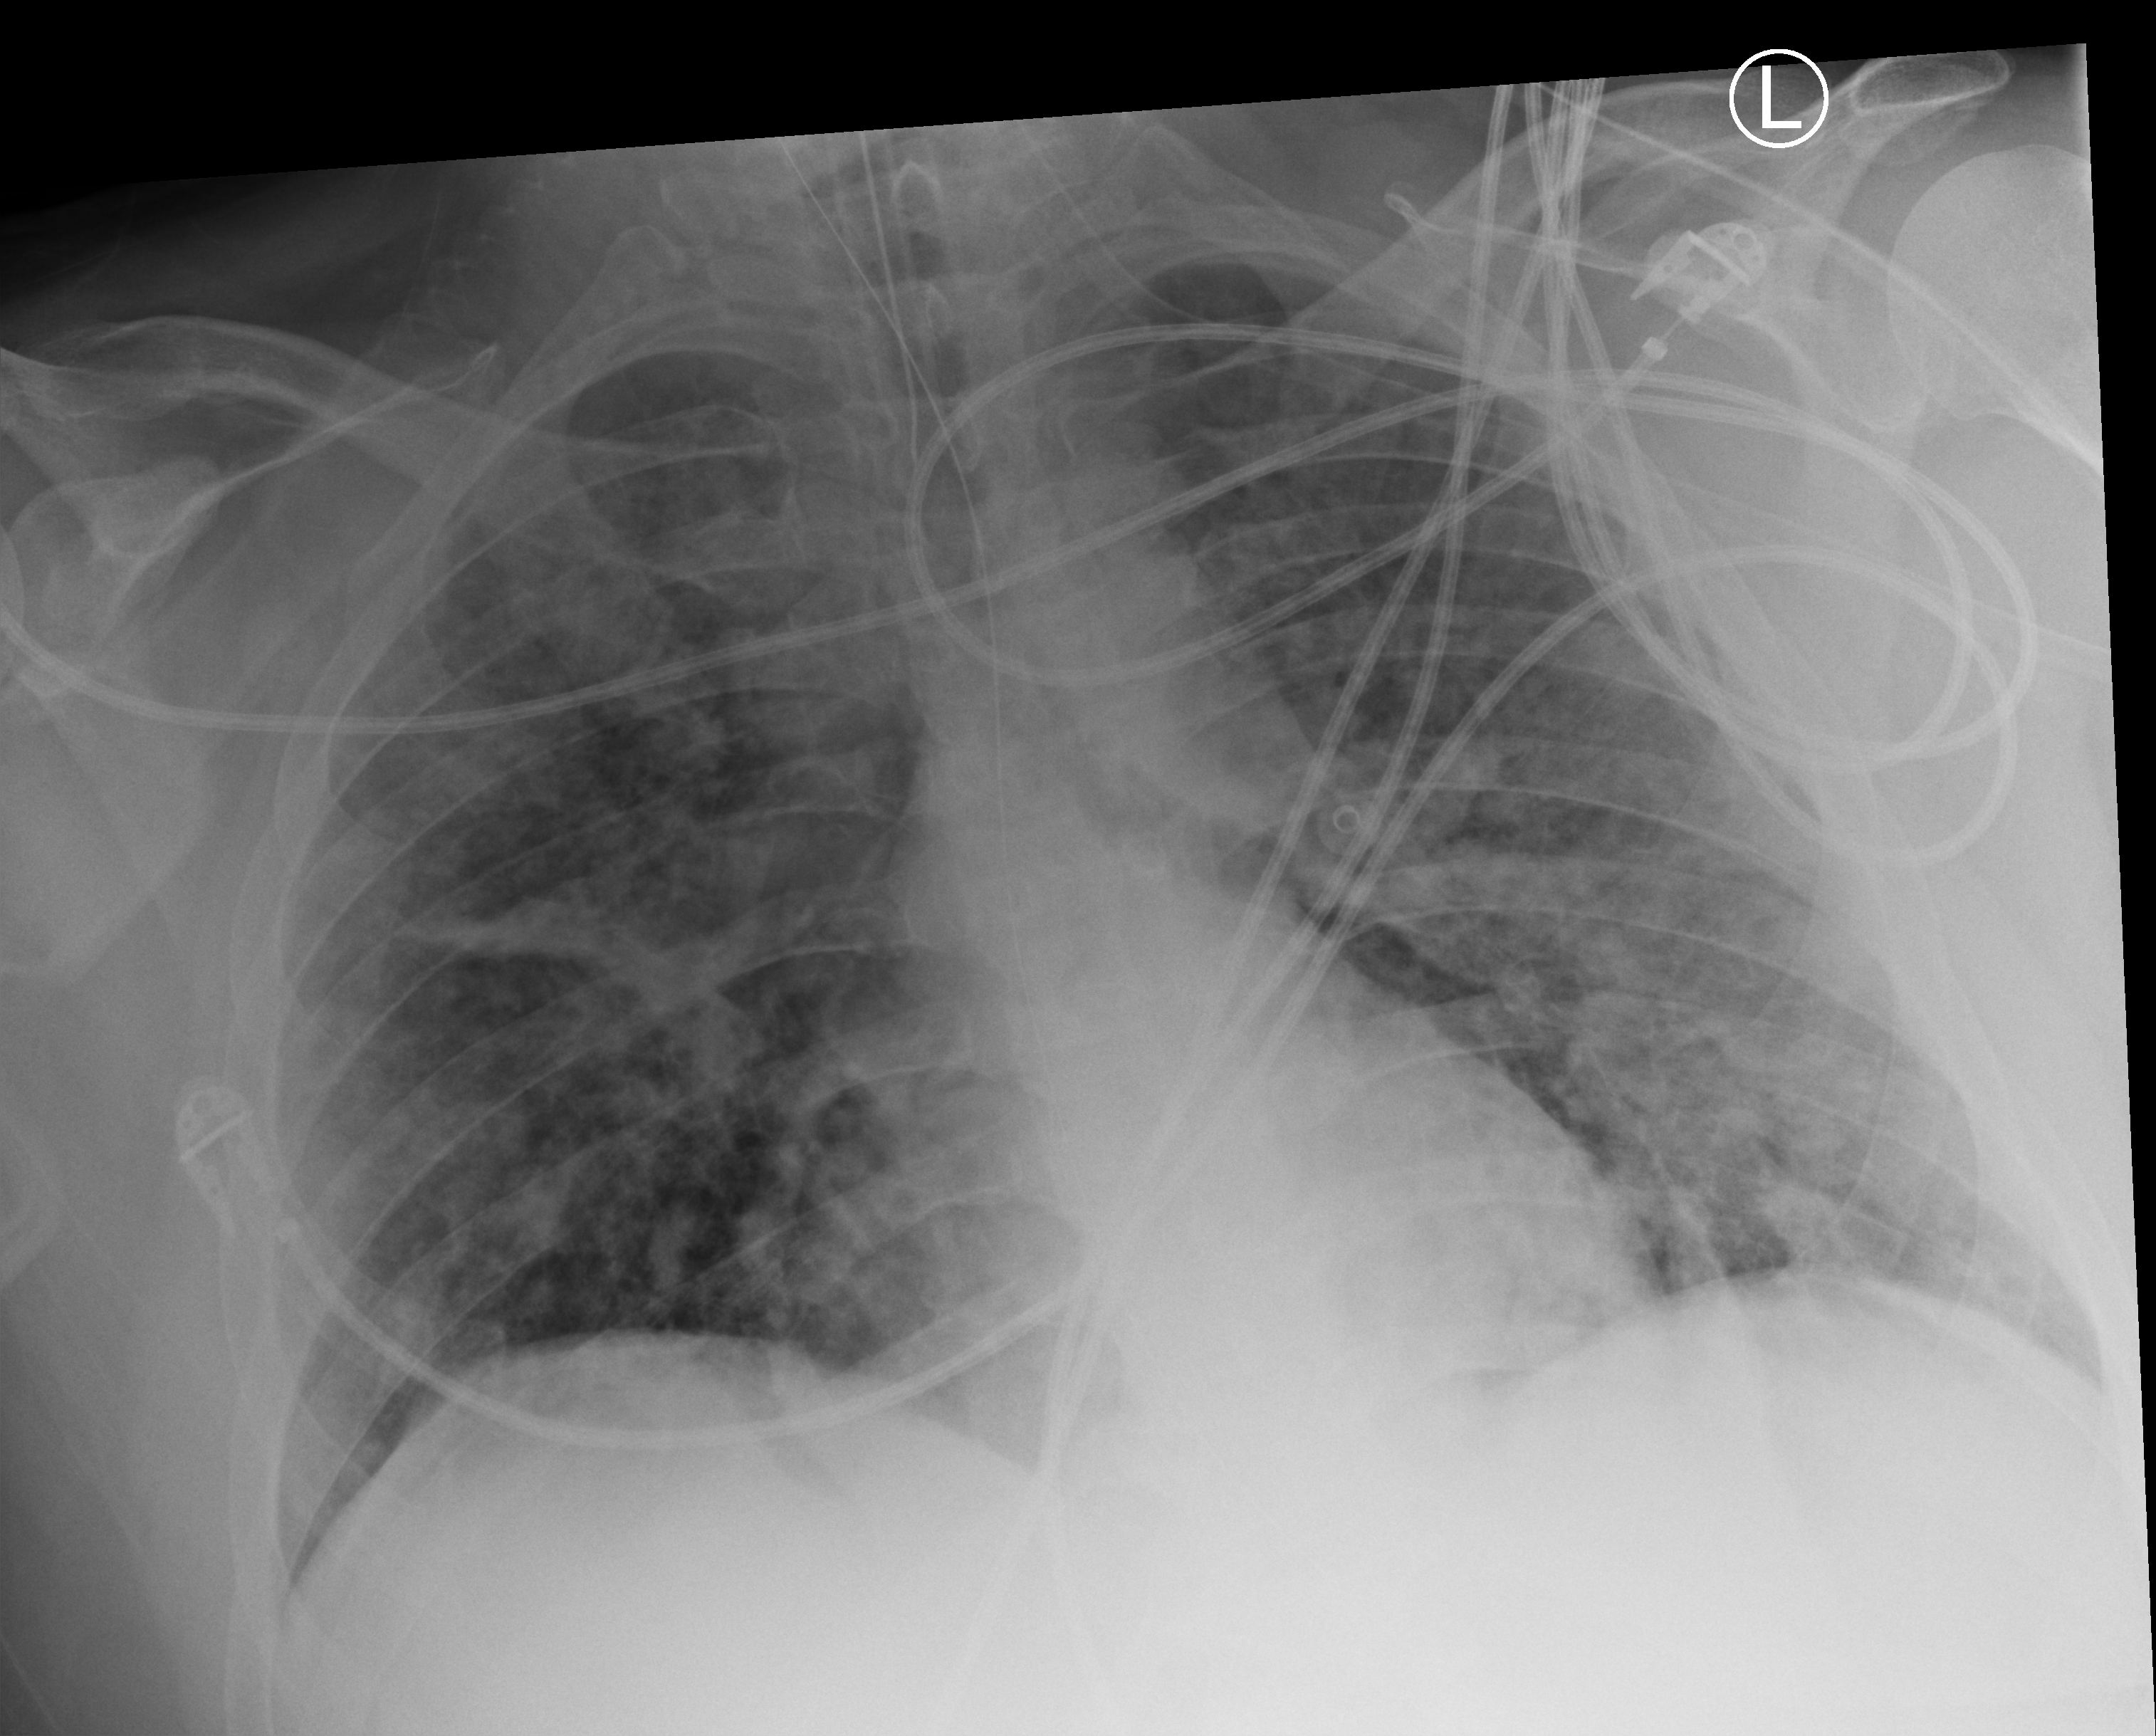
Chest X-ray, frontal view.
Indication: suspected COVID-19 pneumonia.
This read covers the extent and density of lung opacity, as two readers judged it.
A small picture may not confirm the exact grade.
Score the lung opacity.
Right lung: mixed opacity, mostly ground-glass, involving over 75%. Left lung: mixed opacity, mostly ground-glass, involving over 75%.